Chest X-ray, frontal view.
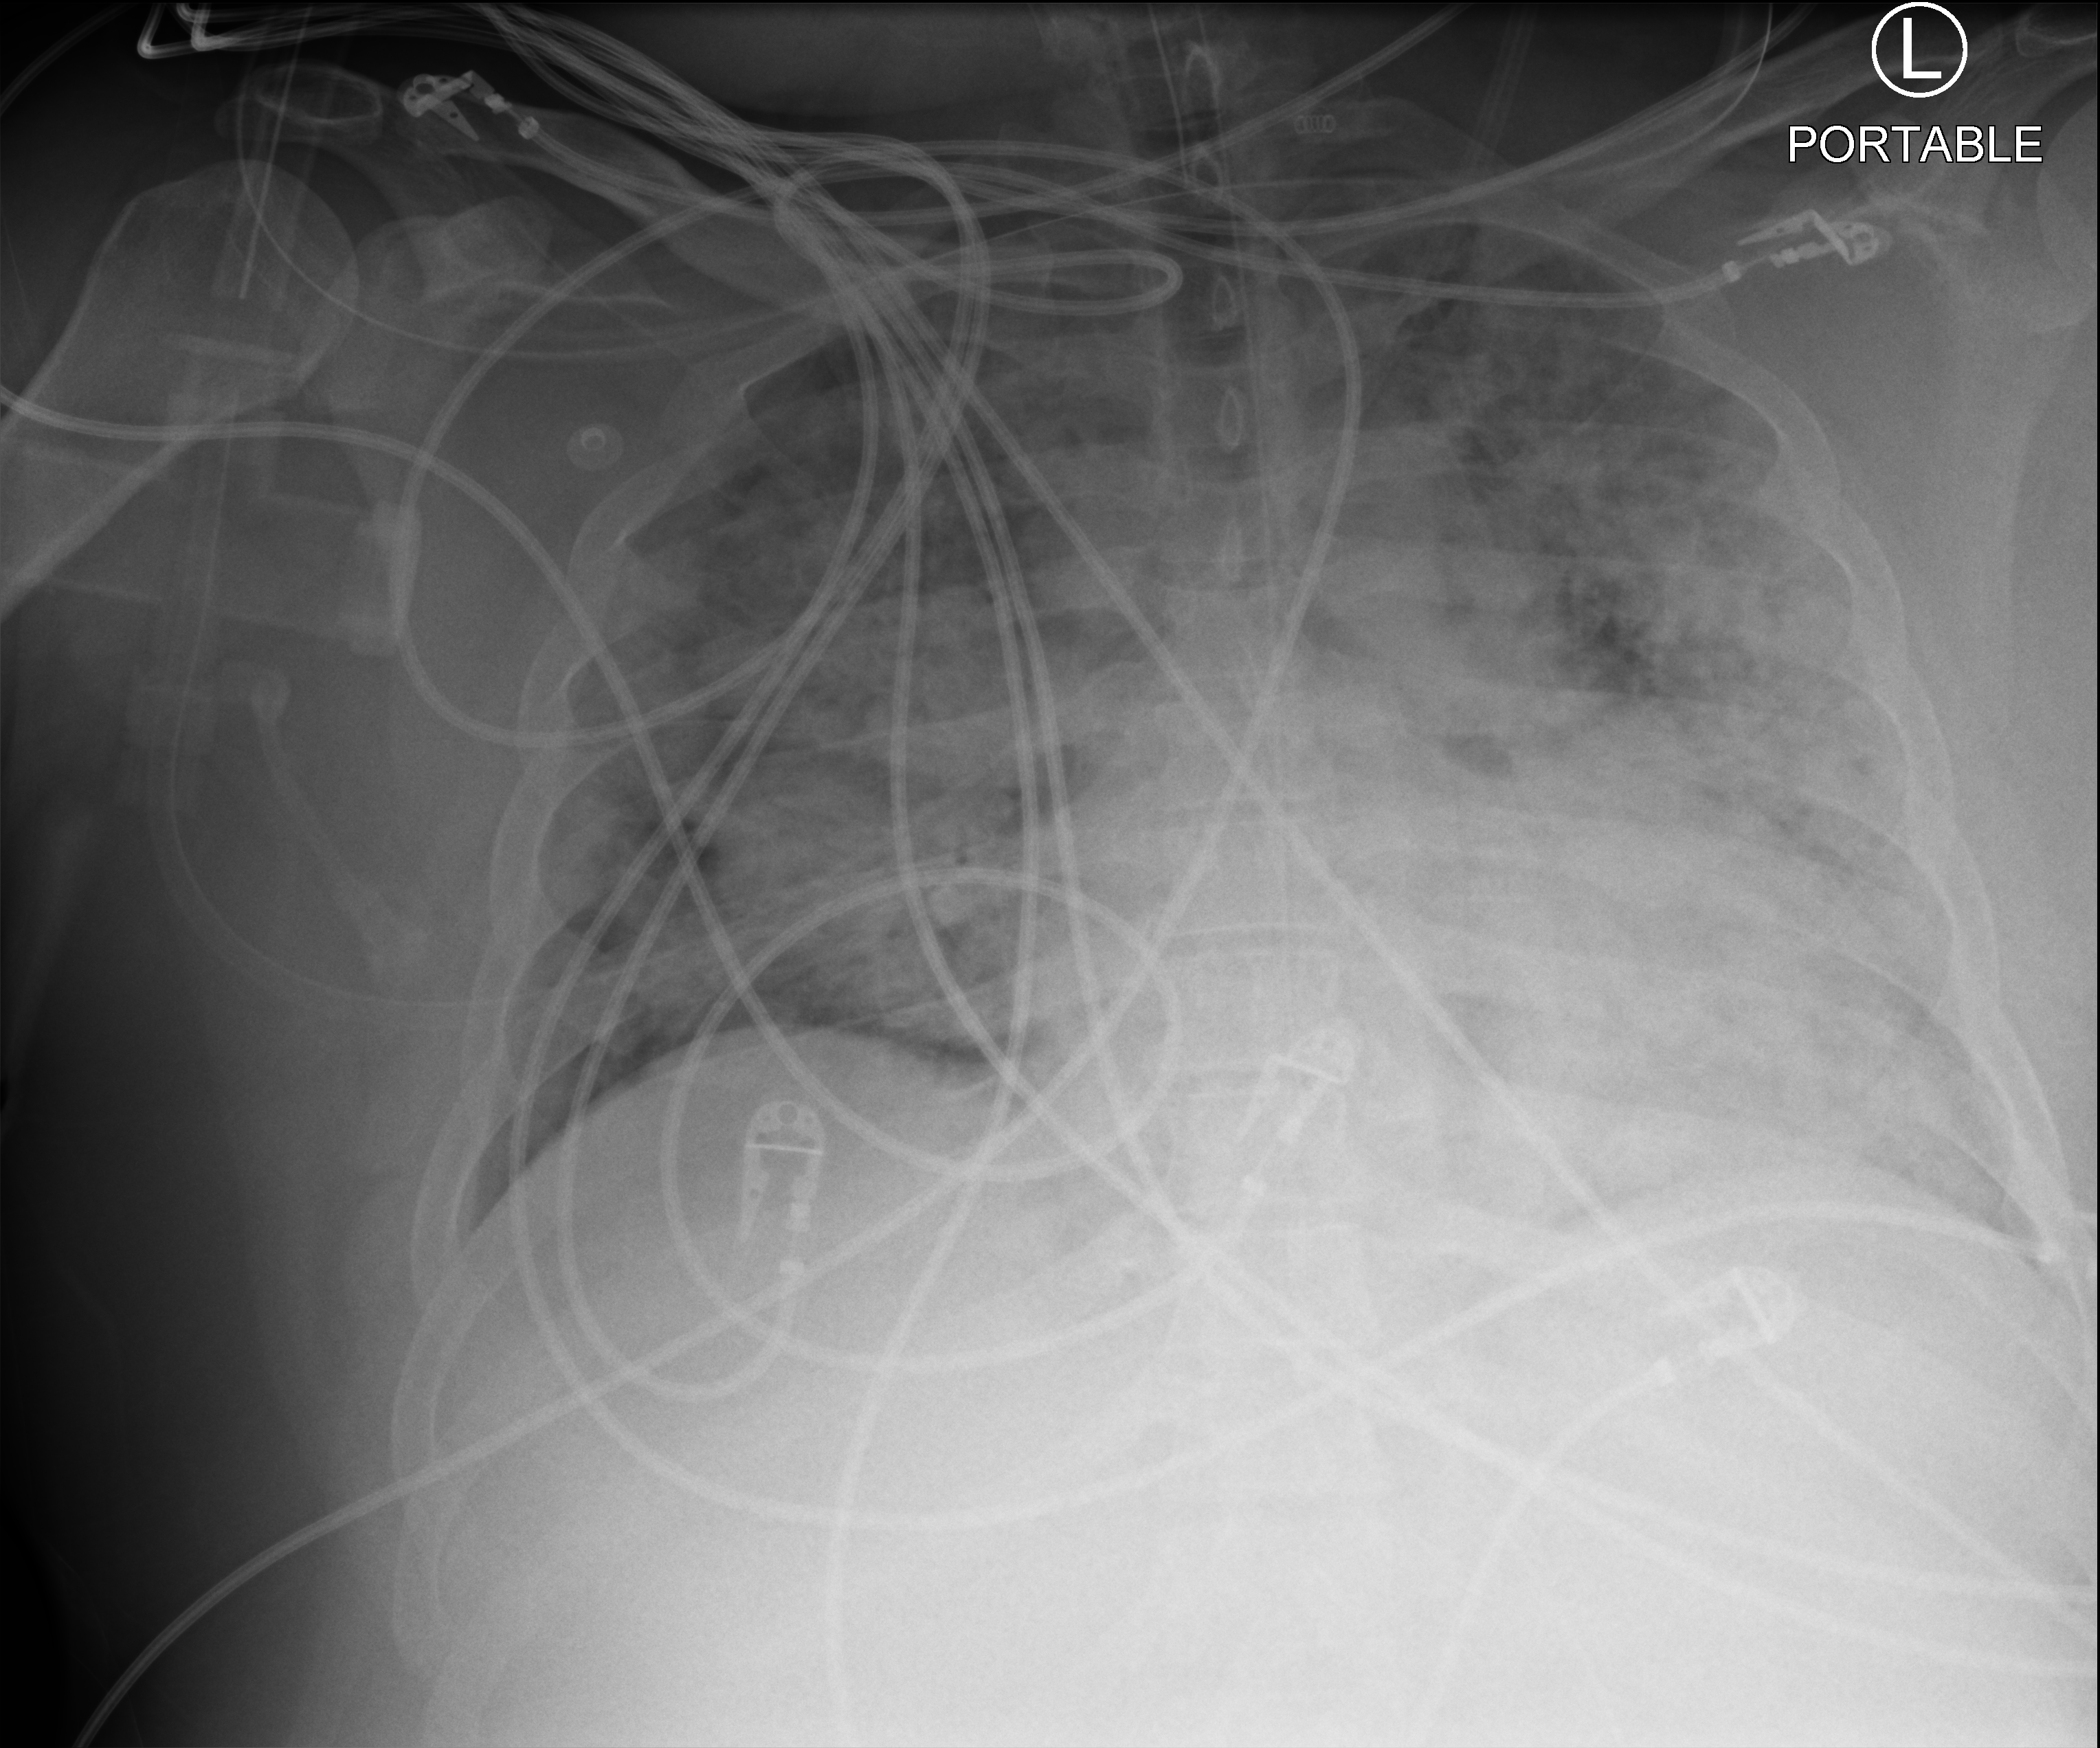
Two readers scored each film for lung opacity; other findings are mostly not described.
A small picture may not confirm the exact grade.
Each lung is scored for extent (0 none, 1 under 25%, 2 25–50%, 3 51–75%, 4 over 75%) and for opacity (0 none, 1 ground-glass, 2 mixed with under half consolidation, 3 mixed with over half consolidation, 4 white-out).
Reader 1: extent right 4, left 4 (total 8); opacity right 3, left 4 (total 7).
Reader 2: extent right 4, left 4 (total 8); opacity right 3, left 4 (total 7).